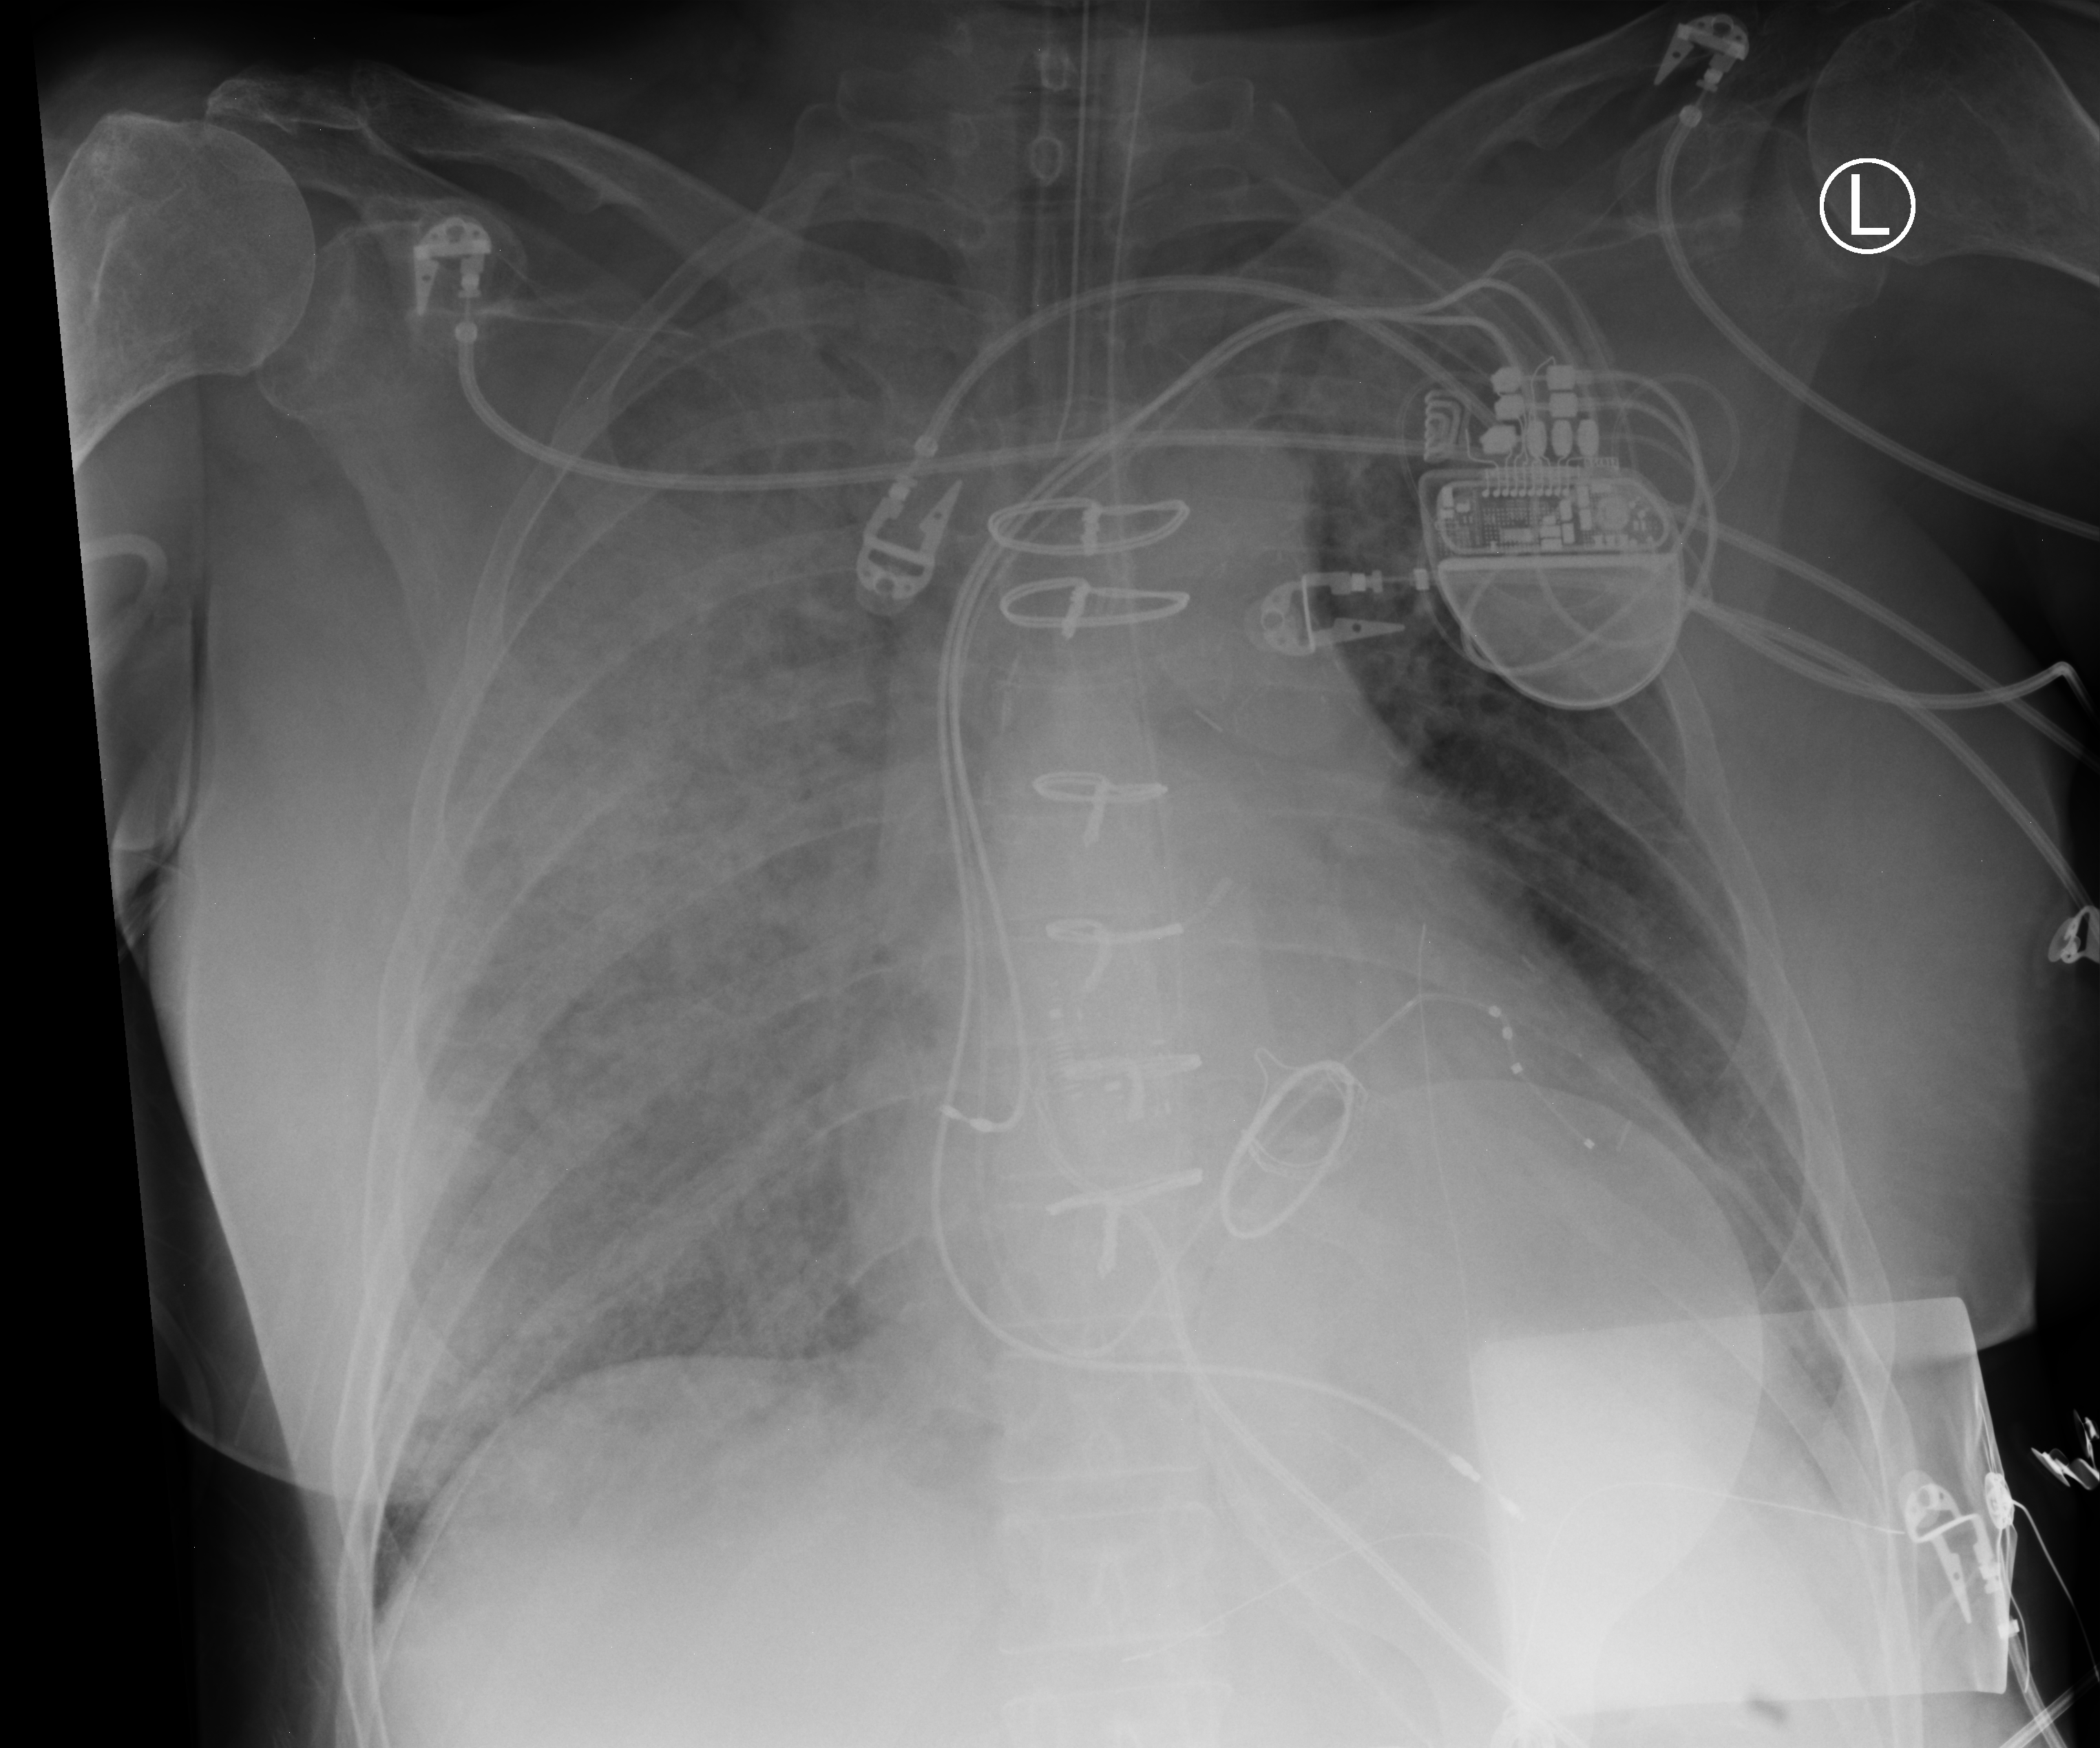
Chest X-ray, frontal view.
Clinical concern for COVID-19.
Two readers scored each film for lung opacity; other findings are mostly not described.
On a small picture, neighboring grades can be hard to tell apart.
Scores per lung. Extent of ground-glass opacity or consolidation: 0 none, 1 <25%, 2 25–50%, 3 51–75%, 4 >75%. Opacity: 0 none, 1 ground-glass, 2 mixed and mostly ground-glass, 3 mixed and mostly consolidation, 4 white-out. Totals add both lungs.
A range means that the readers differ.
Right lung extent 4, opacity 3–4; left lung extent 1–2, opacity 1. Mean totals: extent 5.5 of 8, opacity 4.5 of 8.